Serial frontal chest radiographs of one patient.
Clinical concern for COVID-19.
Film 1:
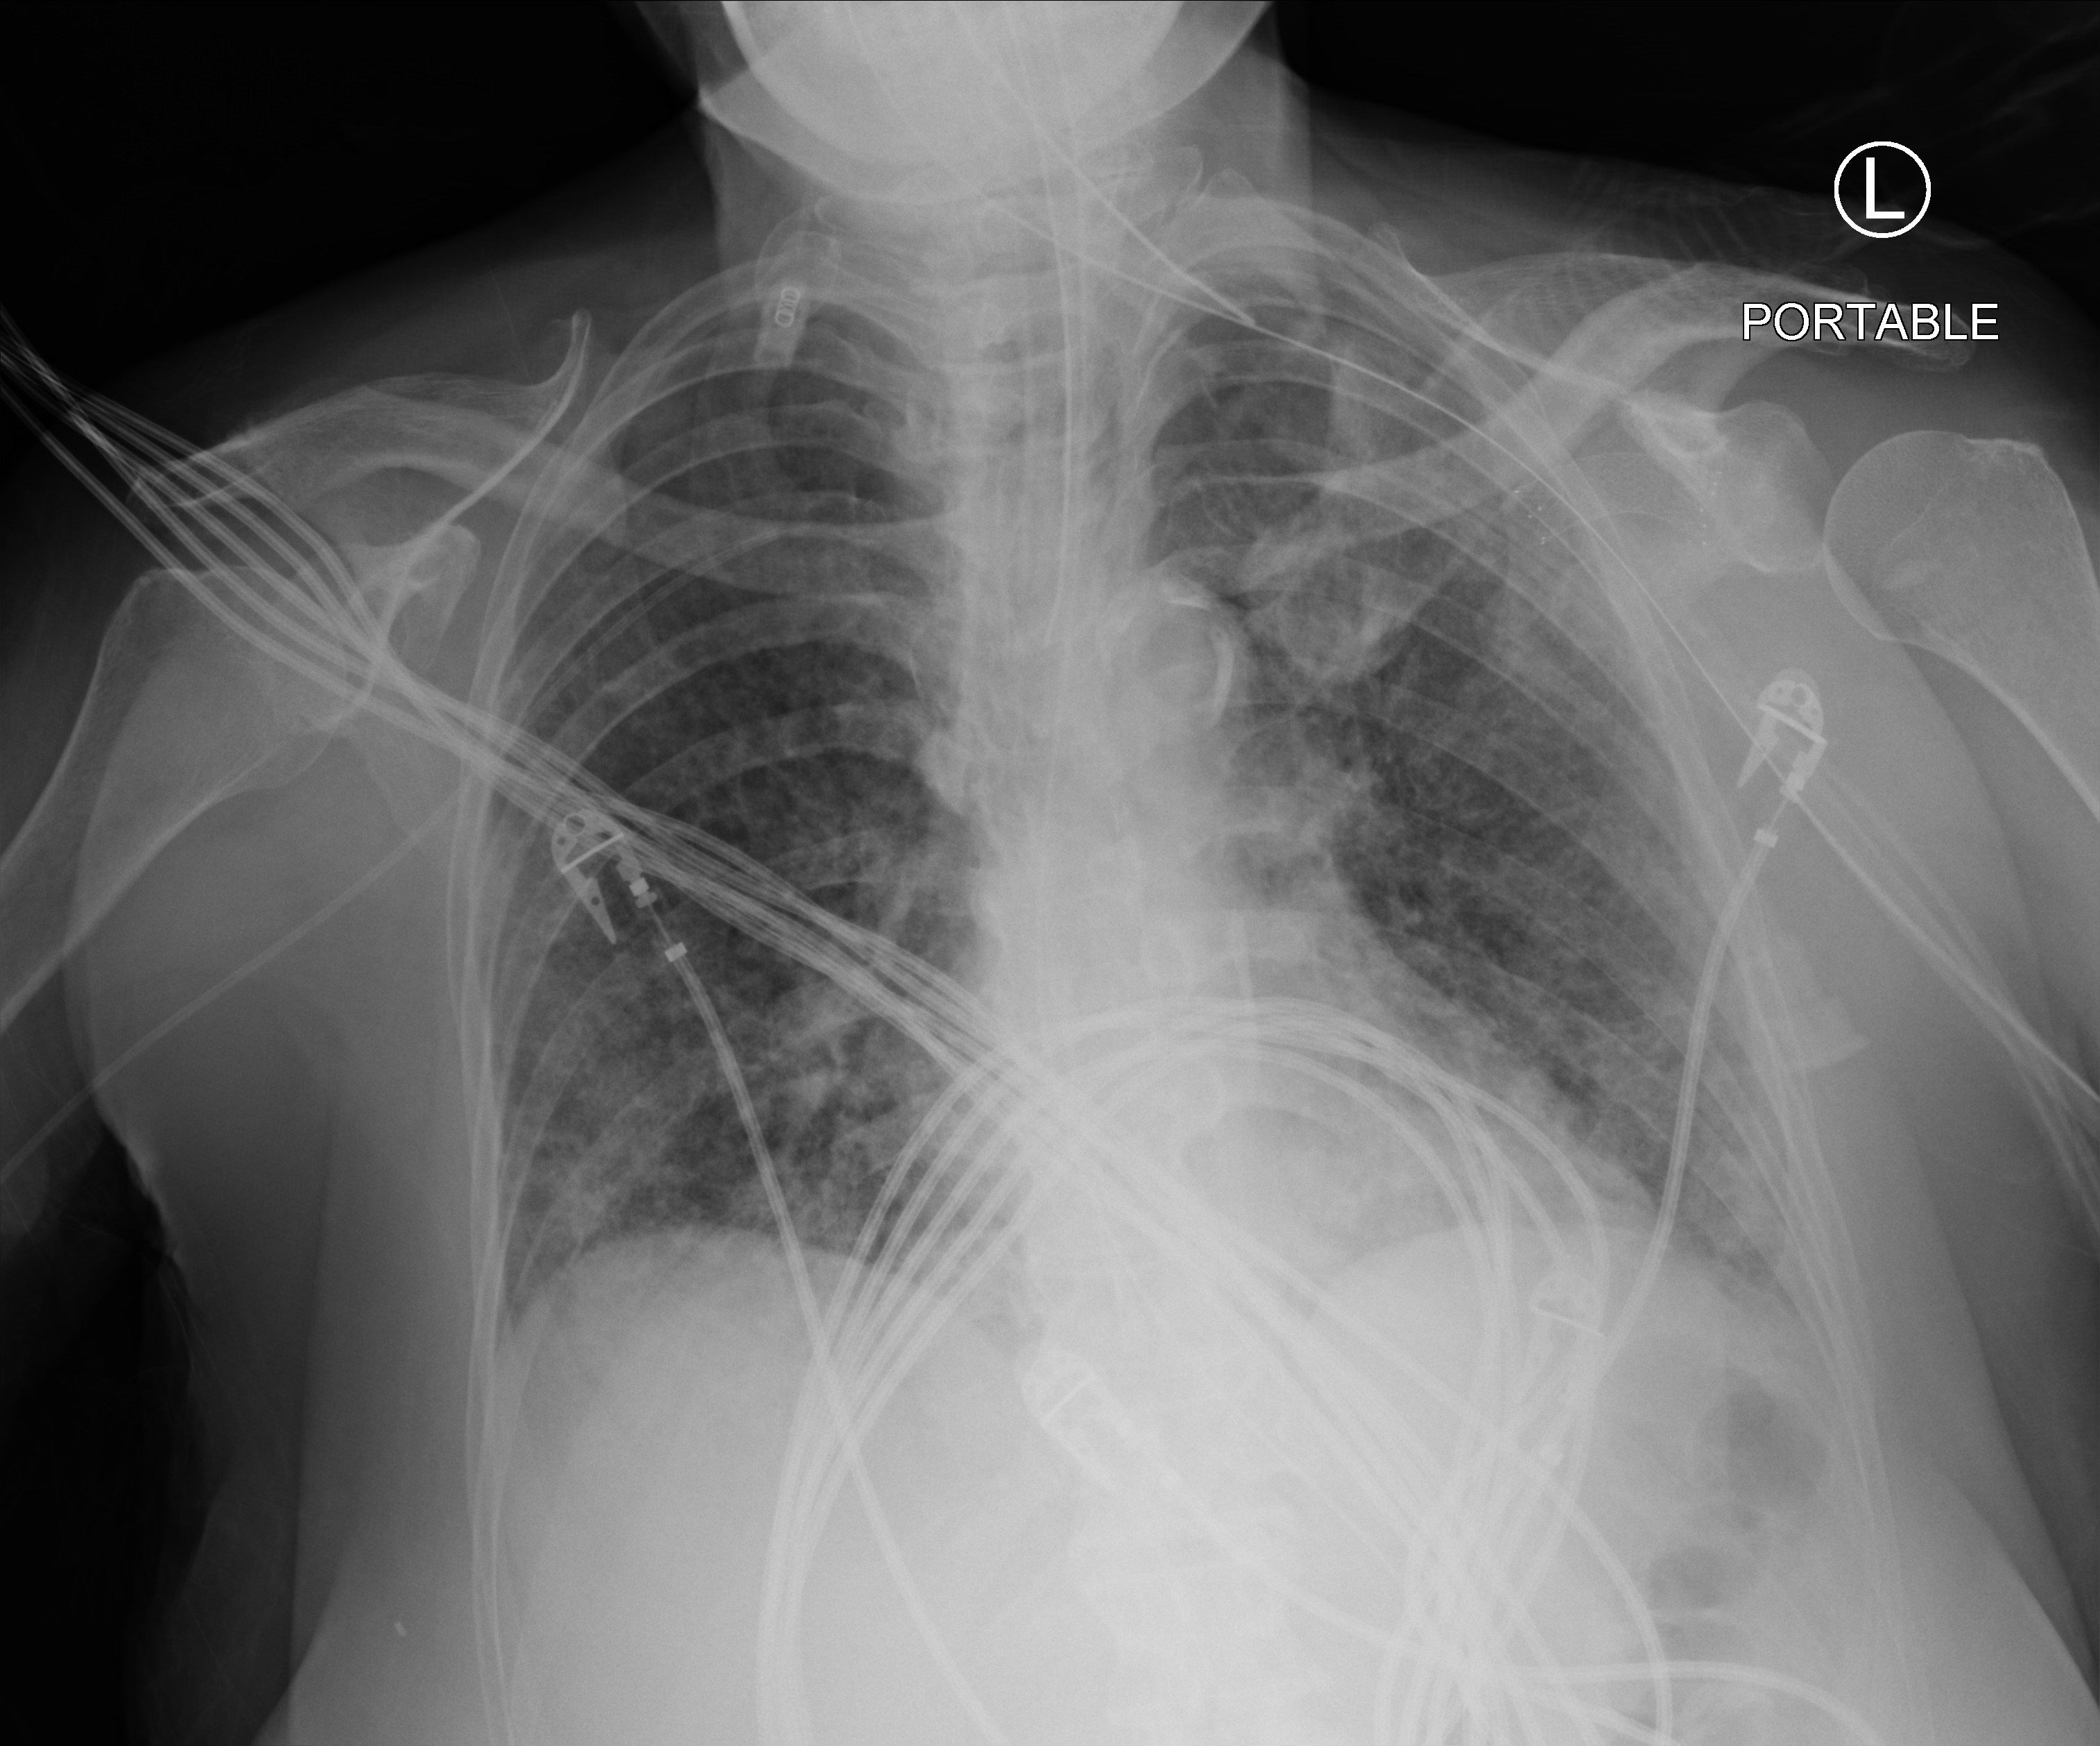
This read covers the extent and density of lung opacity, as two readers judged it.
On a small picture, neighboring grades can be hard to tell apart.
Right lung: mixed opacity, mostly ground-glass, involving 51–100% (readers differ). Left lung: mixed opacity, mostly ground-glass, involving 51–100% (readers differ).
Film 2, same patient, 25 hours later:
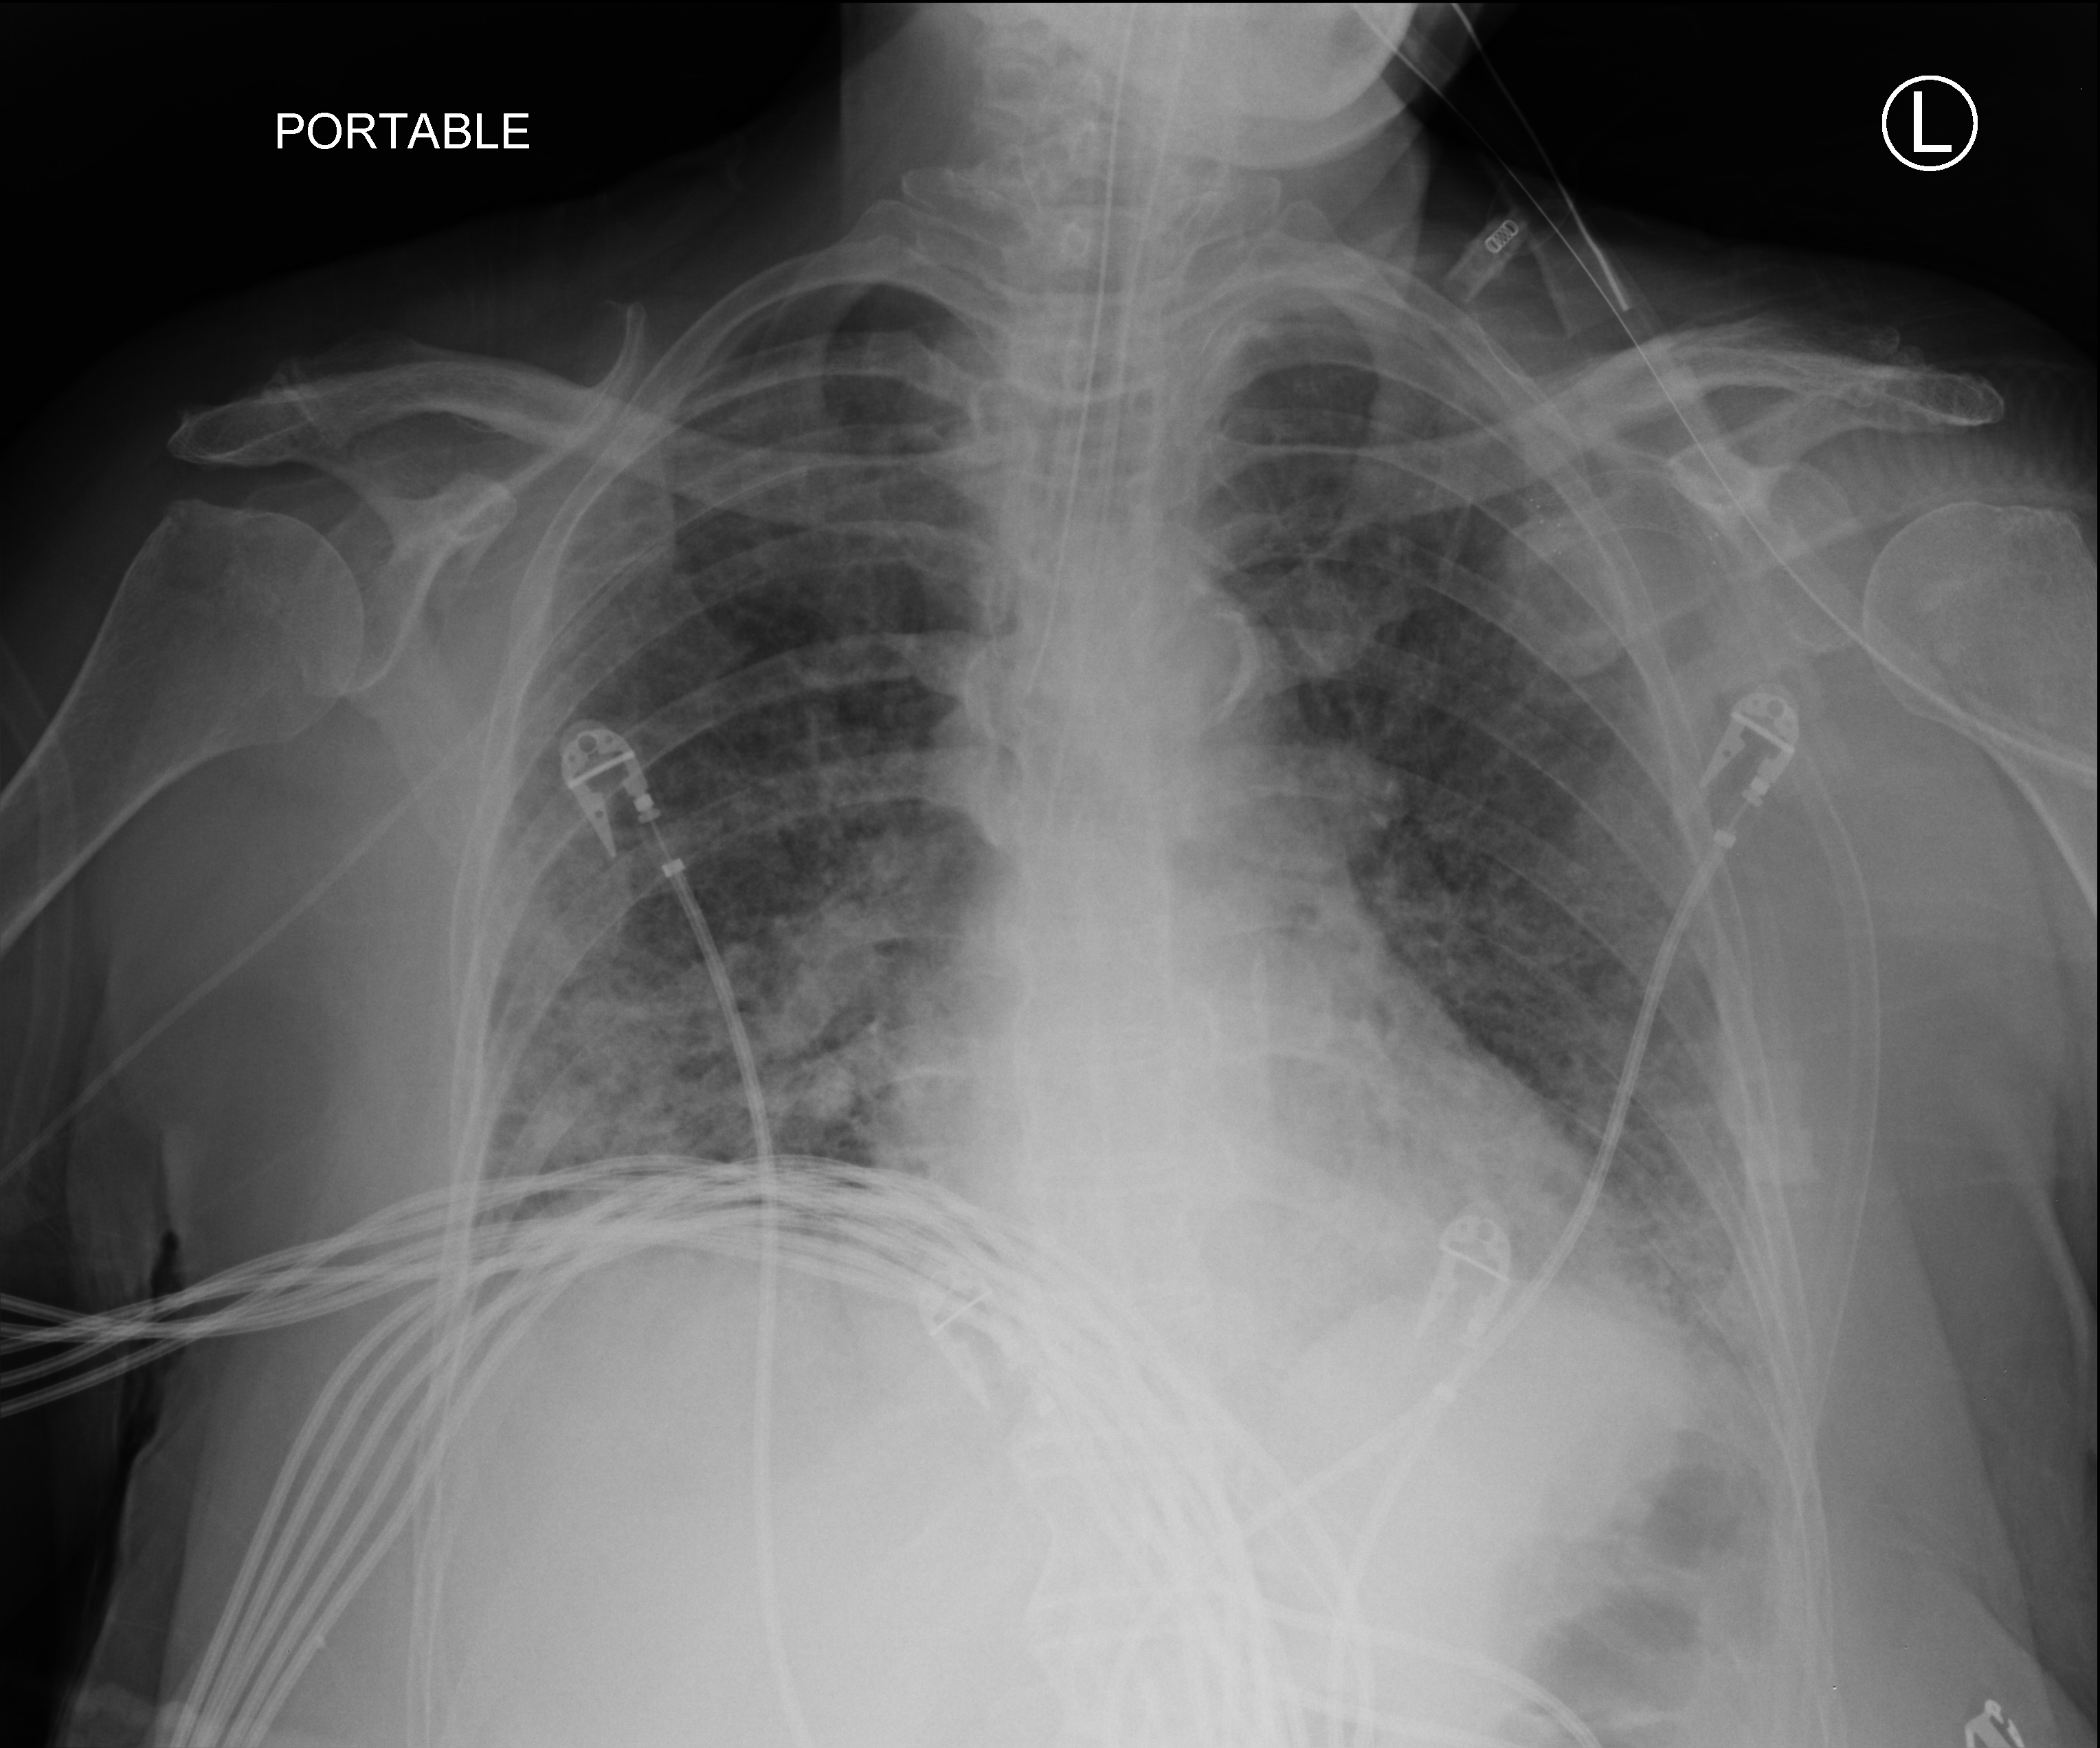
Right lung: mixed opacity, mostly ground-glass, involving 25–50%. Left lung: ground-glass opacity, involving 25–75% (readers differ).
Mean total extent fell from 7 of 8 on the first film to 4.5 on the last.